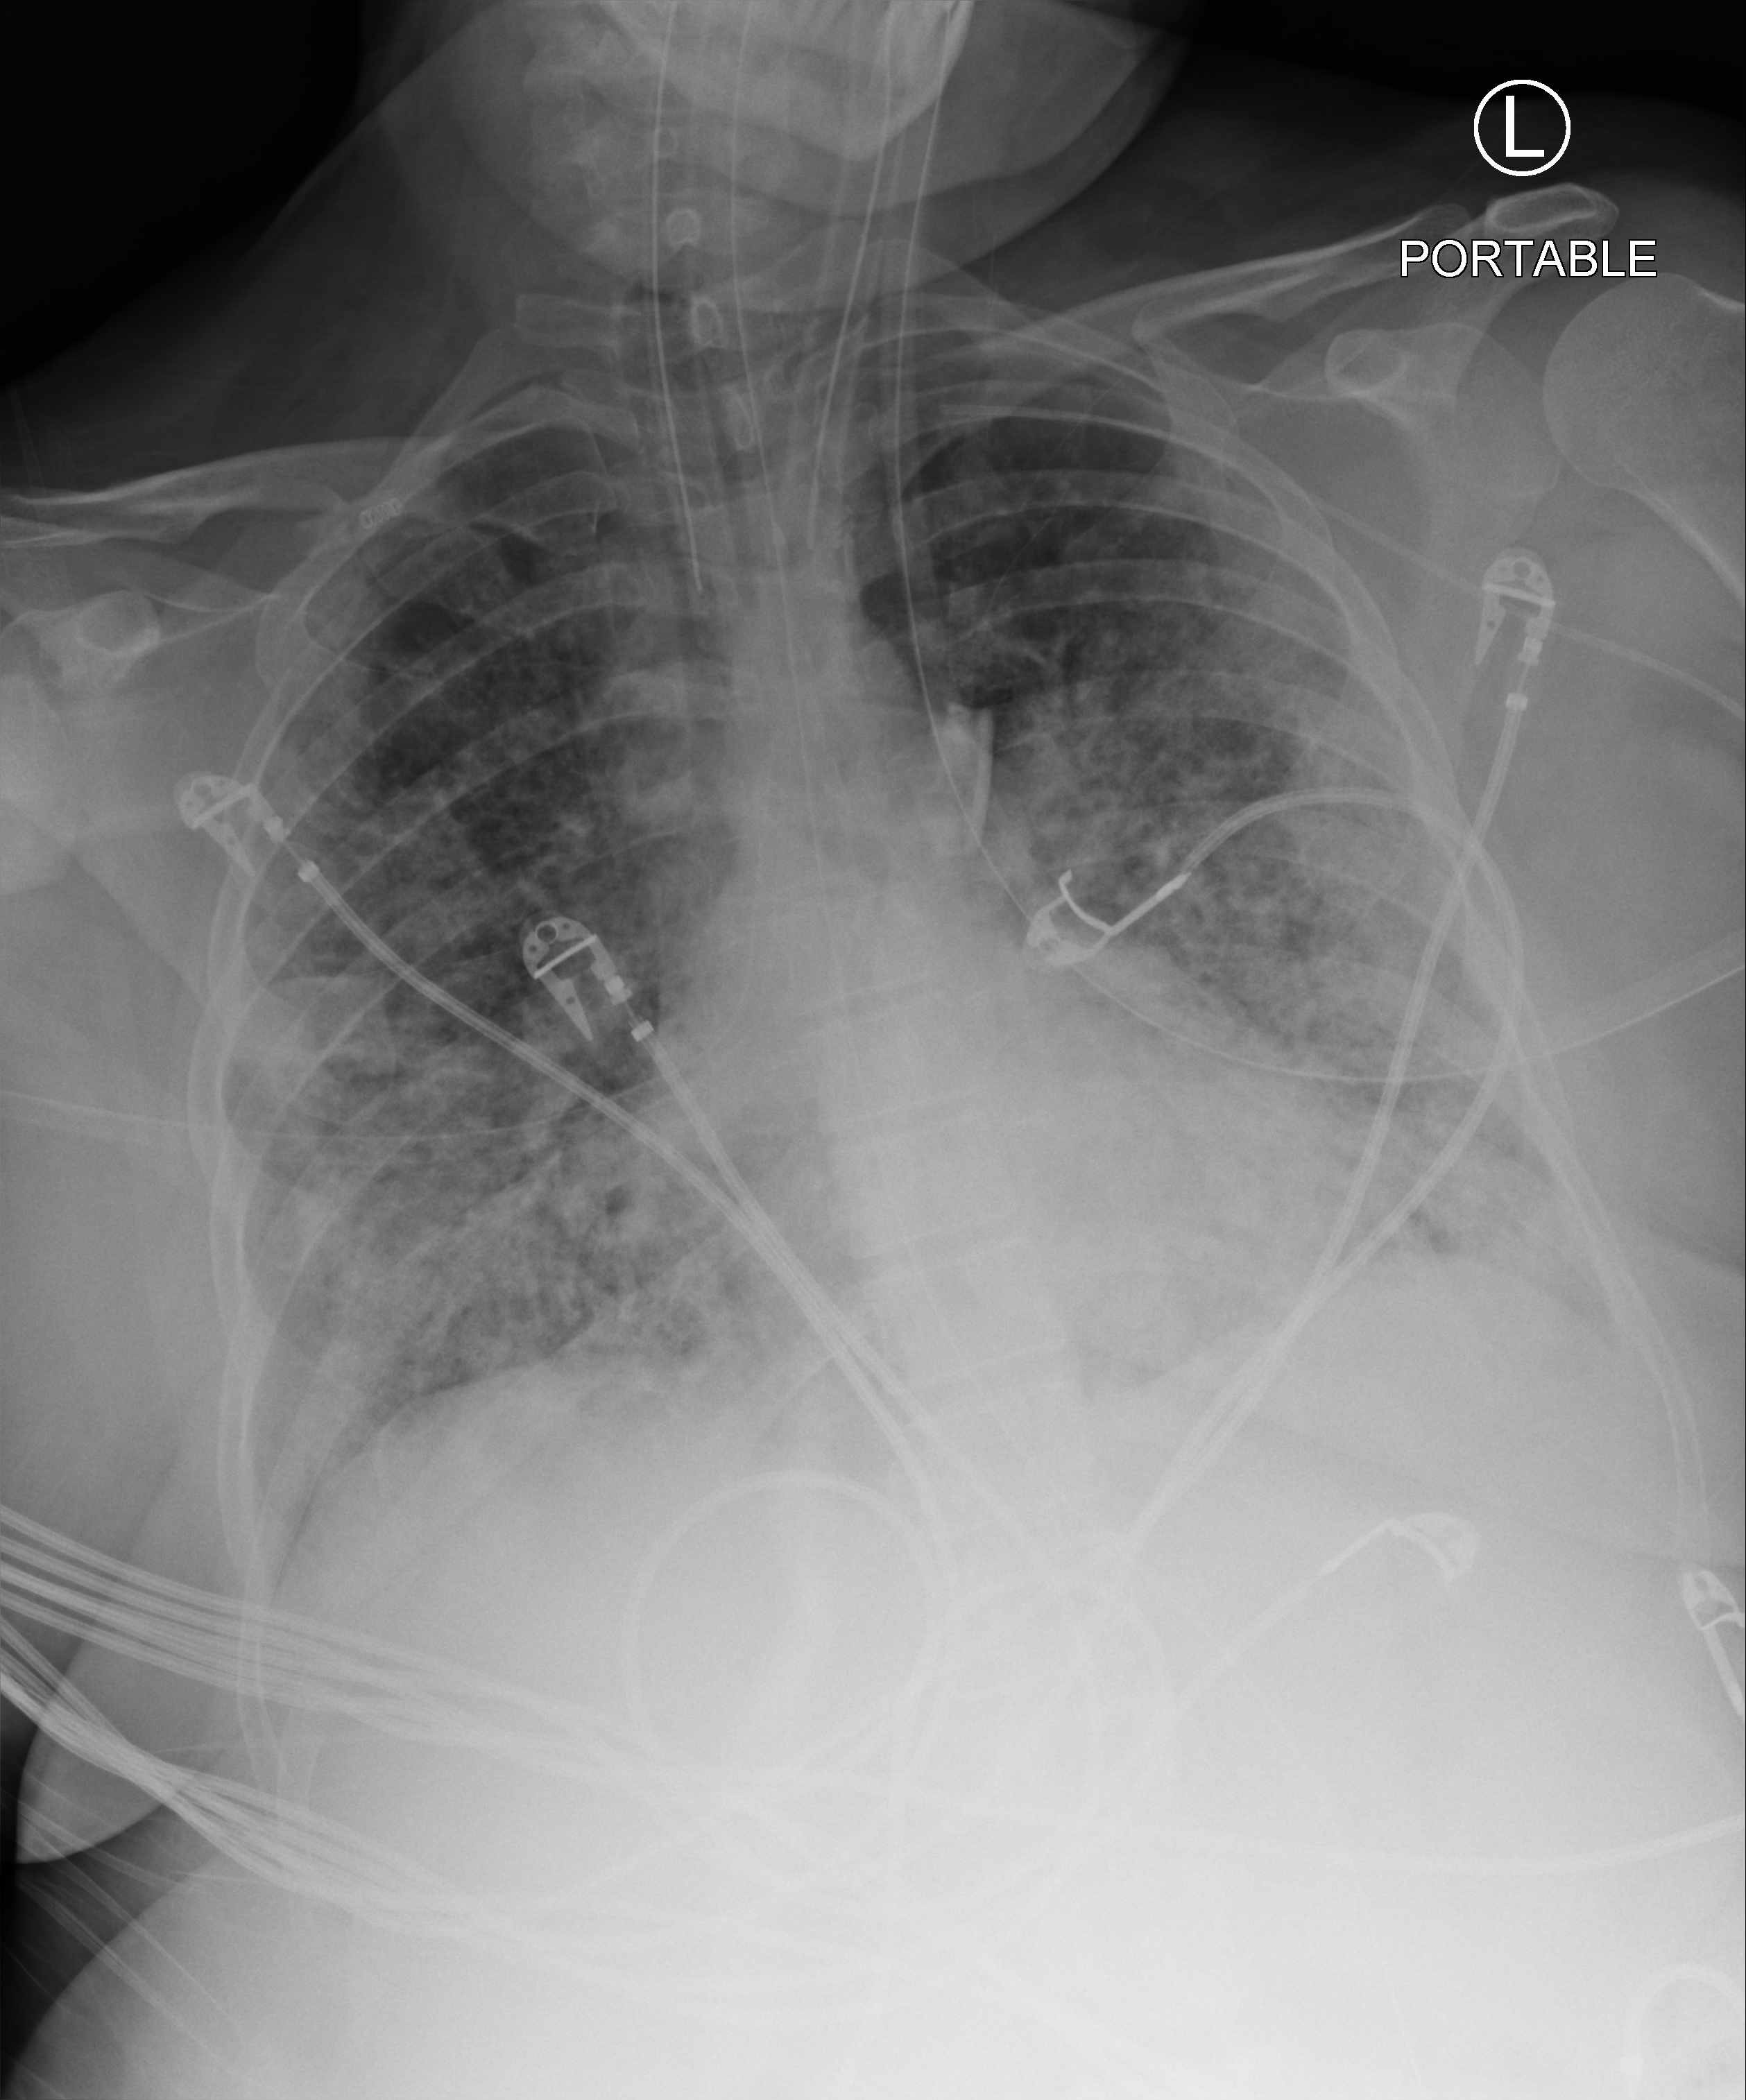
Chest X-ray, frontal view.
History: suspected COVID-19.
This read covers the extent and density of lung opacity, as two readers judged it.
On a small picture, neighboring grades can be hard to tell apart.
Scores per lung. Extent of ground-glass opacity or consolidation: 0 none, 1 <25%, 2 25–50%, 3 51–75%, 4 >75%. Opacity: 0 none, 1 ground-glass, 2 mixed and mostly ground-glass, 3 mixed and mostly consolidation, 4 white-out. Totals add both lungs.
{"reads": [{"right_extent": 4, "right_opacity": 2, "left_extent": 4, "left_opacity": 2}, {"right_extent": 4, "right_opacity": 2, "left_extent": 4, "left_opacity": 2}]}